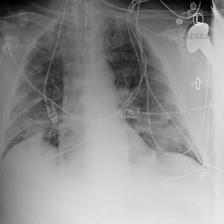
Frontal chest radiograph.
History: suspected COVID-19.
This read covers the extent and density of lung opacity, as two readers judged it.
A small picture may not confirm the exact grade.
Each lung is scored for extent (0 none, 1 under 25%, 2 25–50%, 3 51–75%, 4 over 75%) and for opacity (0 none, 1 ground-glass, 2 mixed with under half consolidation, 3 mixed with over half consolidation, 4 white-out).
Reader 1: extent right 3, left 2 (total 5); opacity right 1, left 1 (total 2).
Reader 2: extent right 3, left 2 (total 5); opacity right 2, left 2 (total 4).